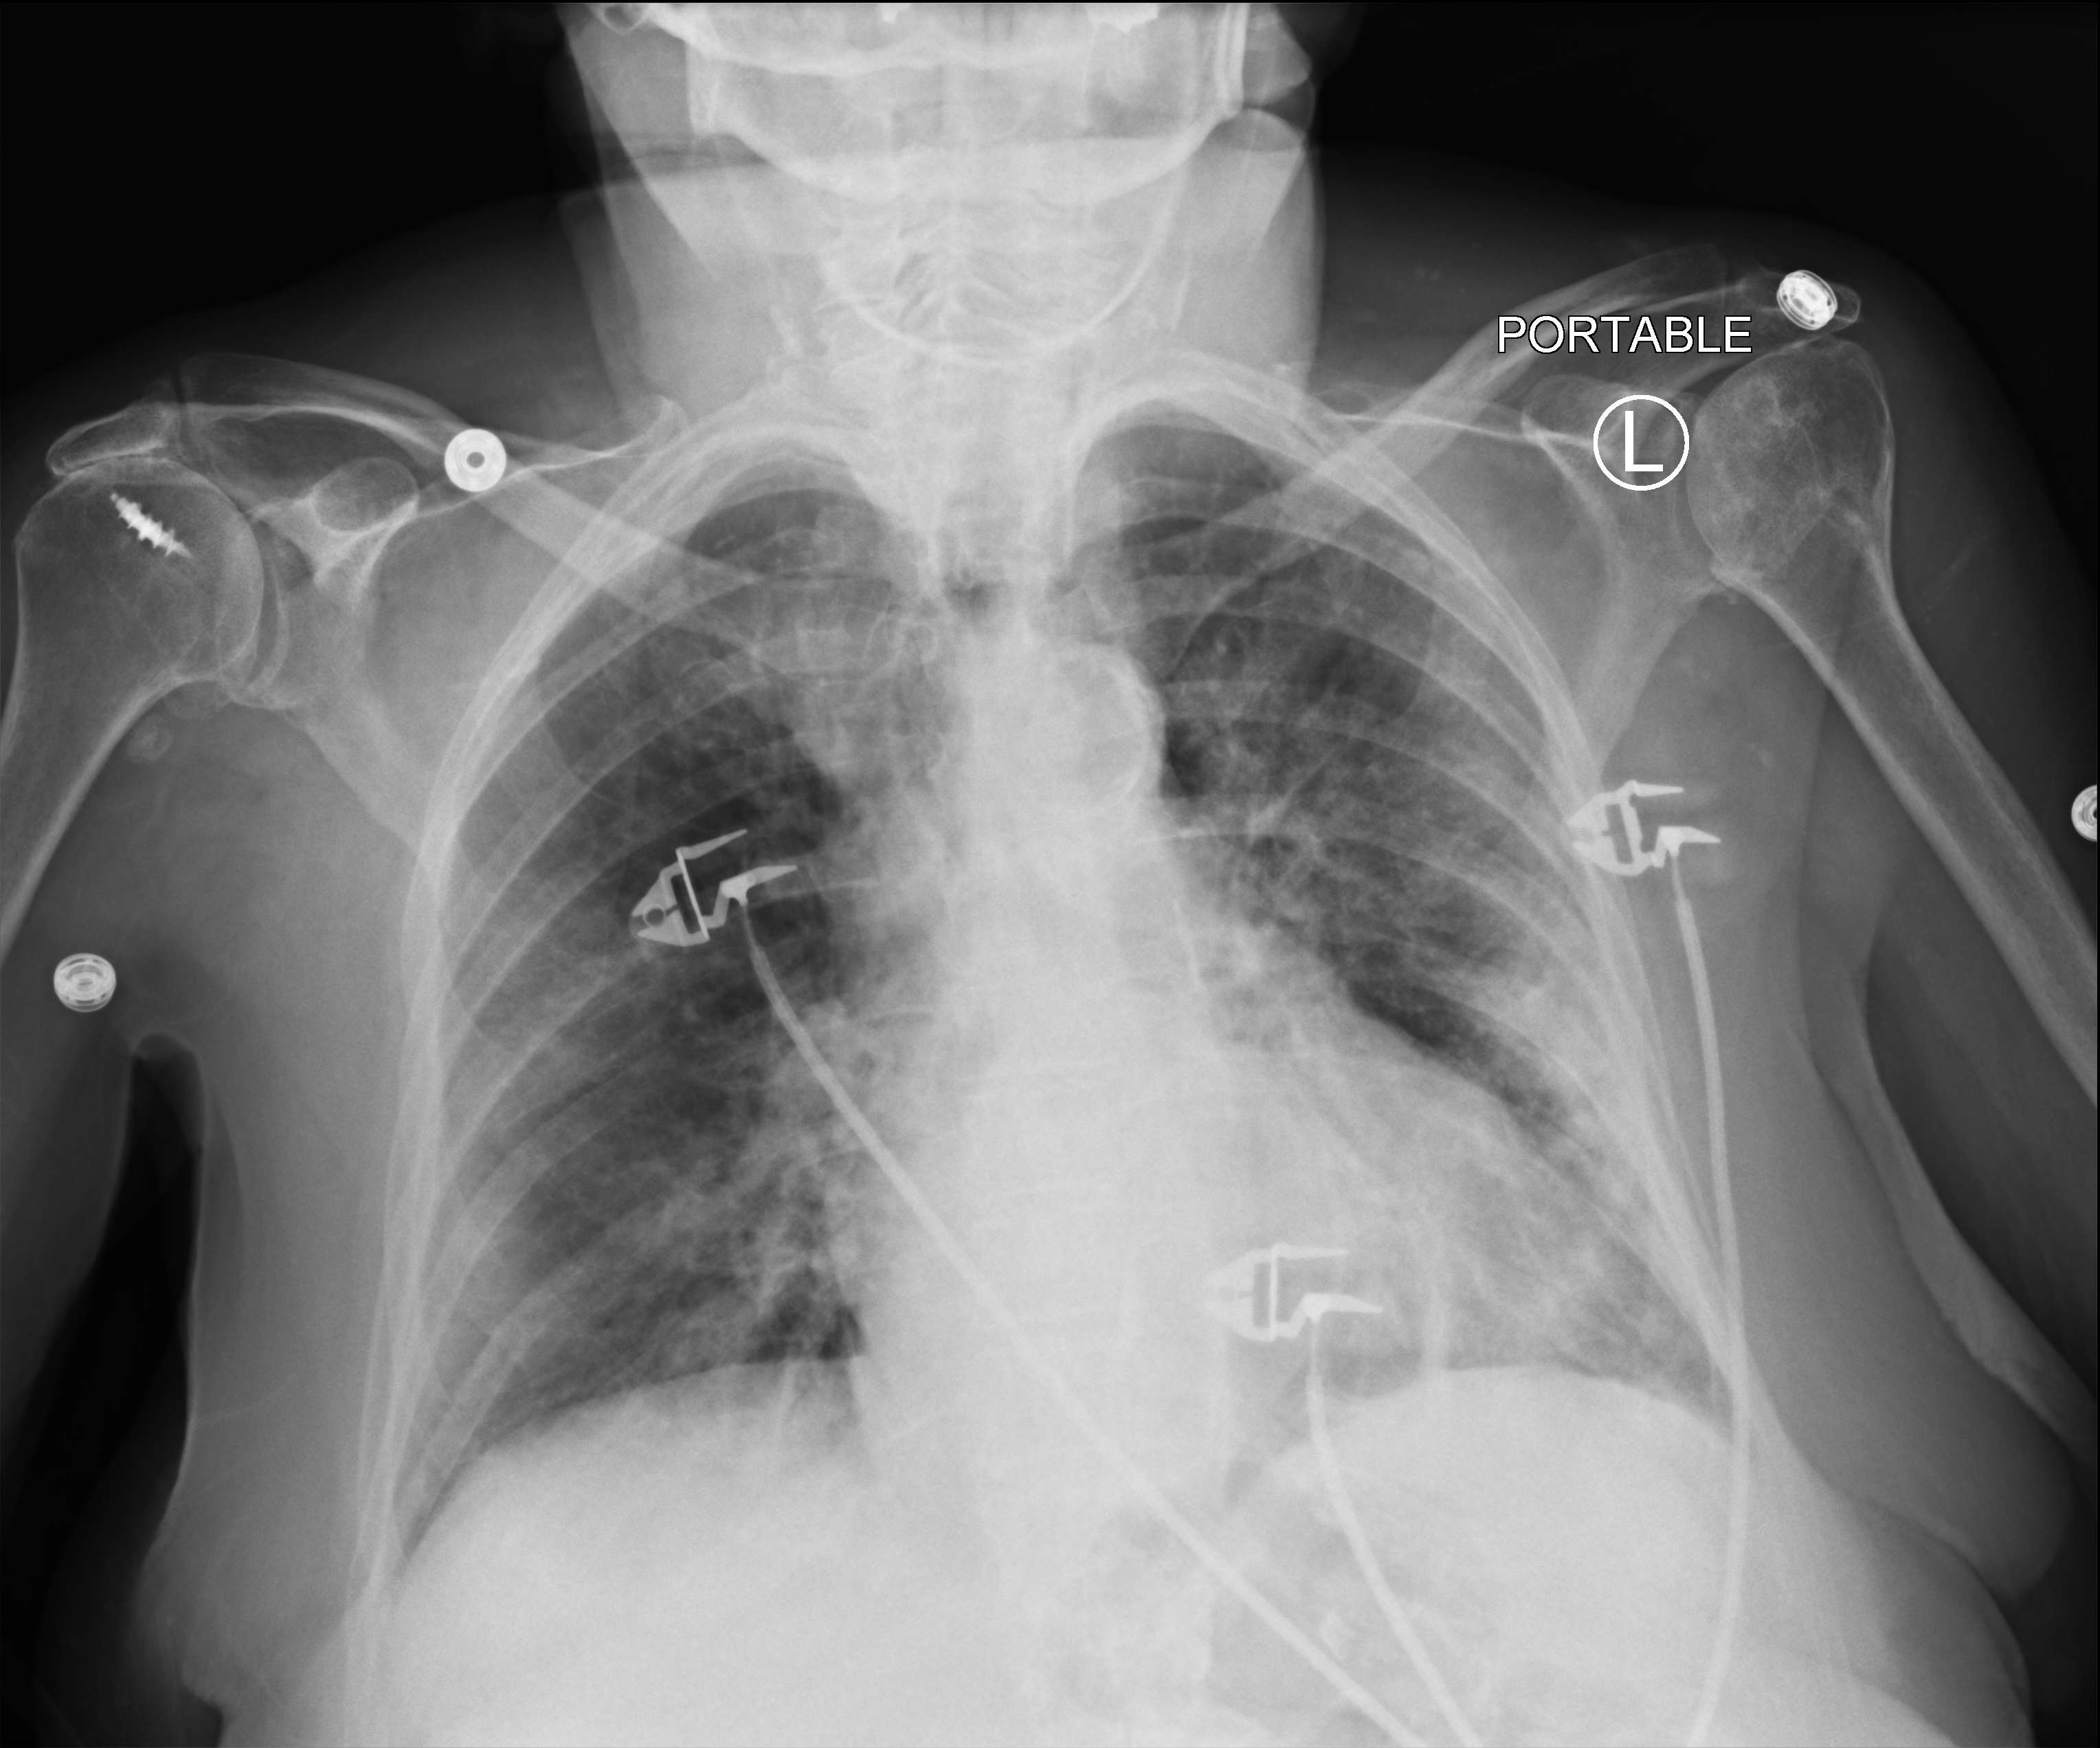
Frontal chest film.
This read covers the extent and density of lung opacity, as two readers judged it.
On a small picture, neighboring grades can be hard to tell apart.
Right lung: ground-glass opacity, involving 25–50%. Left lung: mixed opacity, mostly ground-glass, involving 25–50%.